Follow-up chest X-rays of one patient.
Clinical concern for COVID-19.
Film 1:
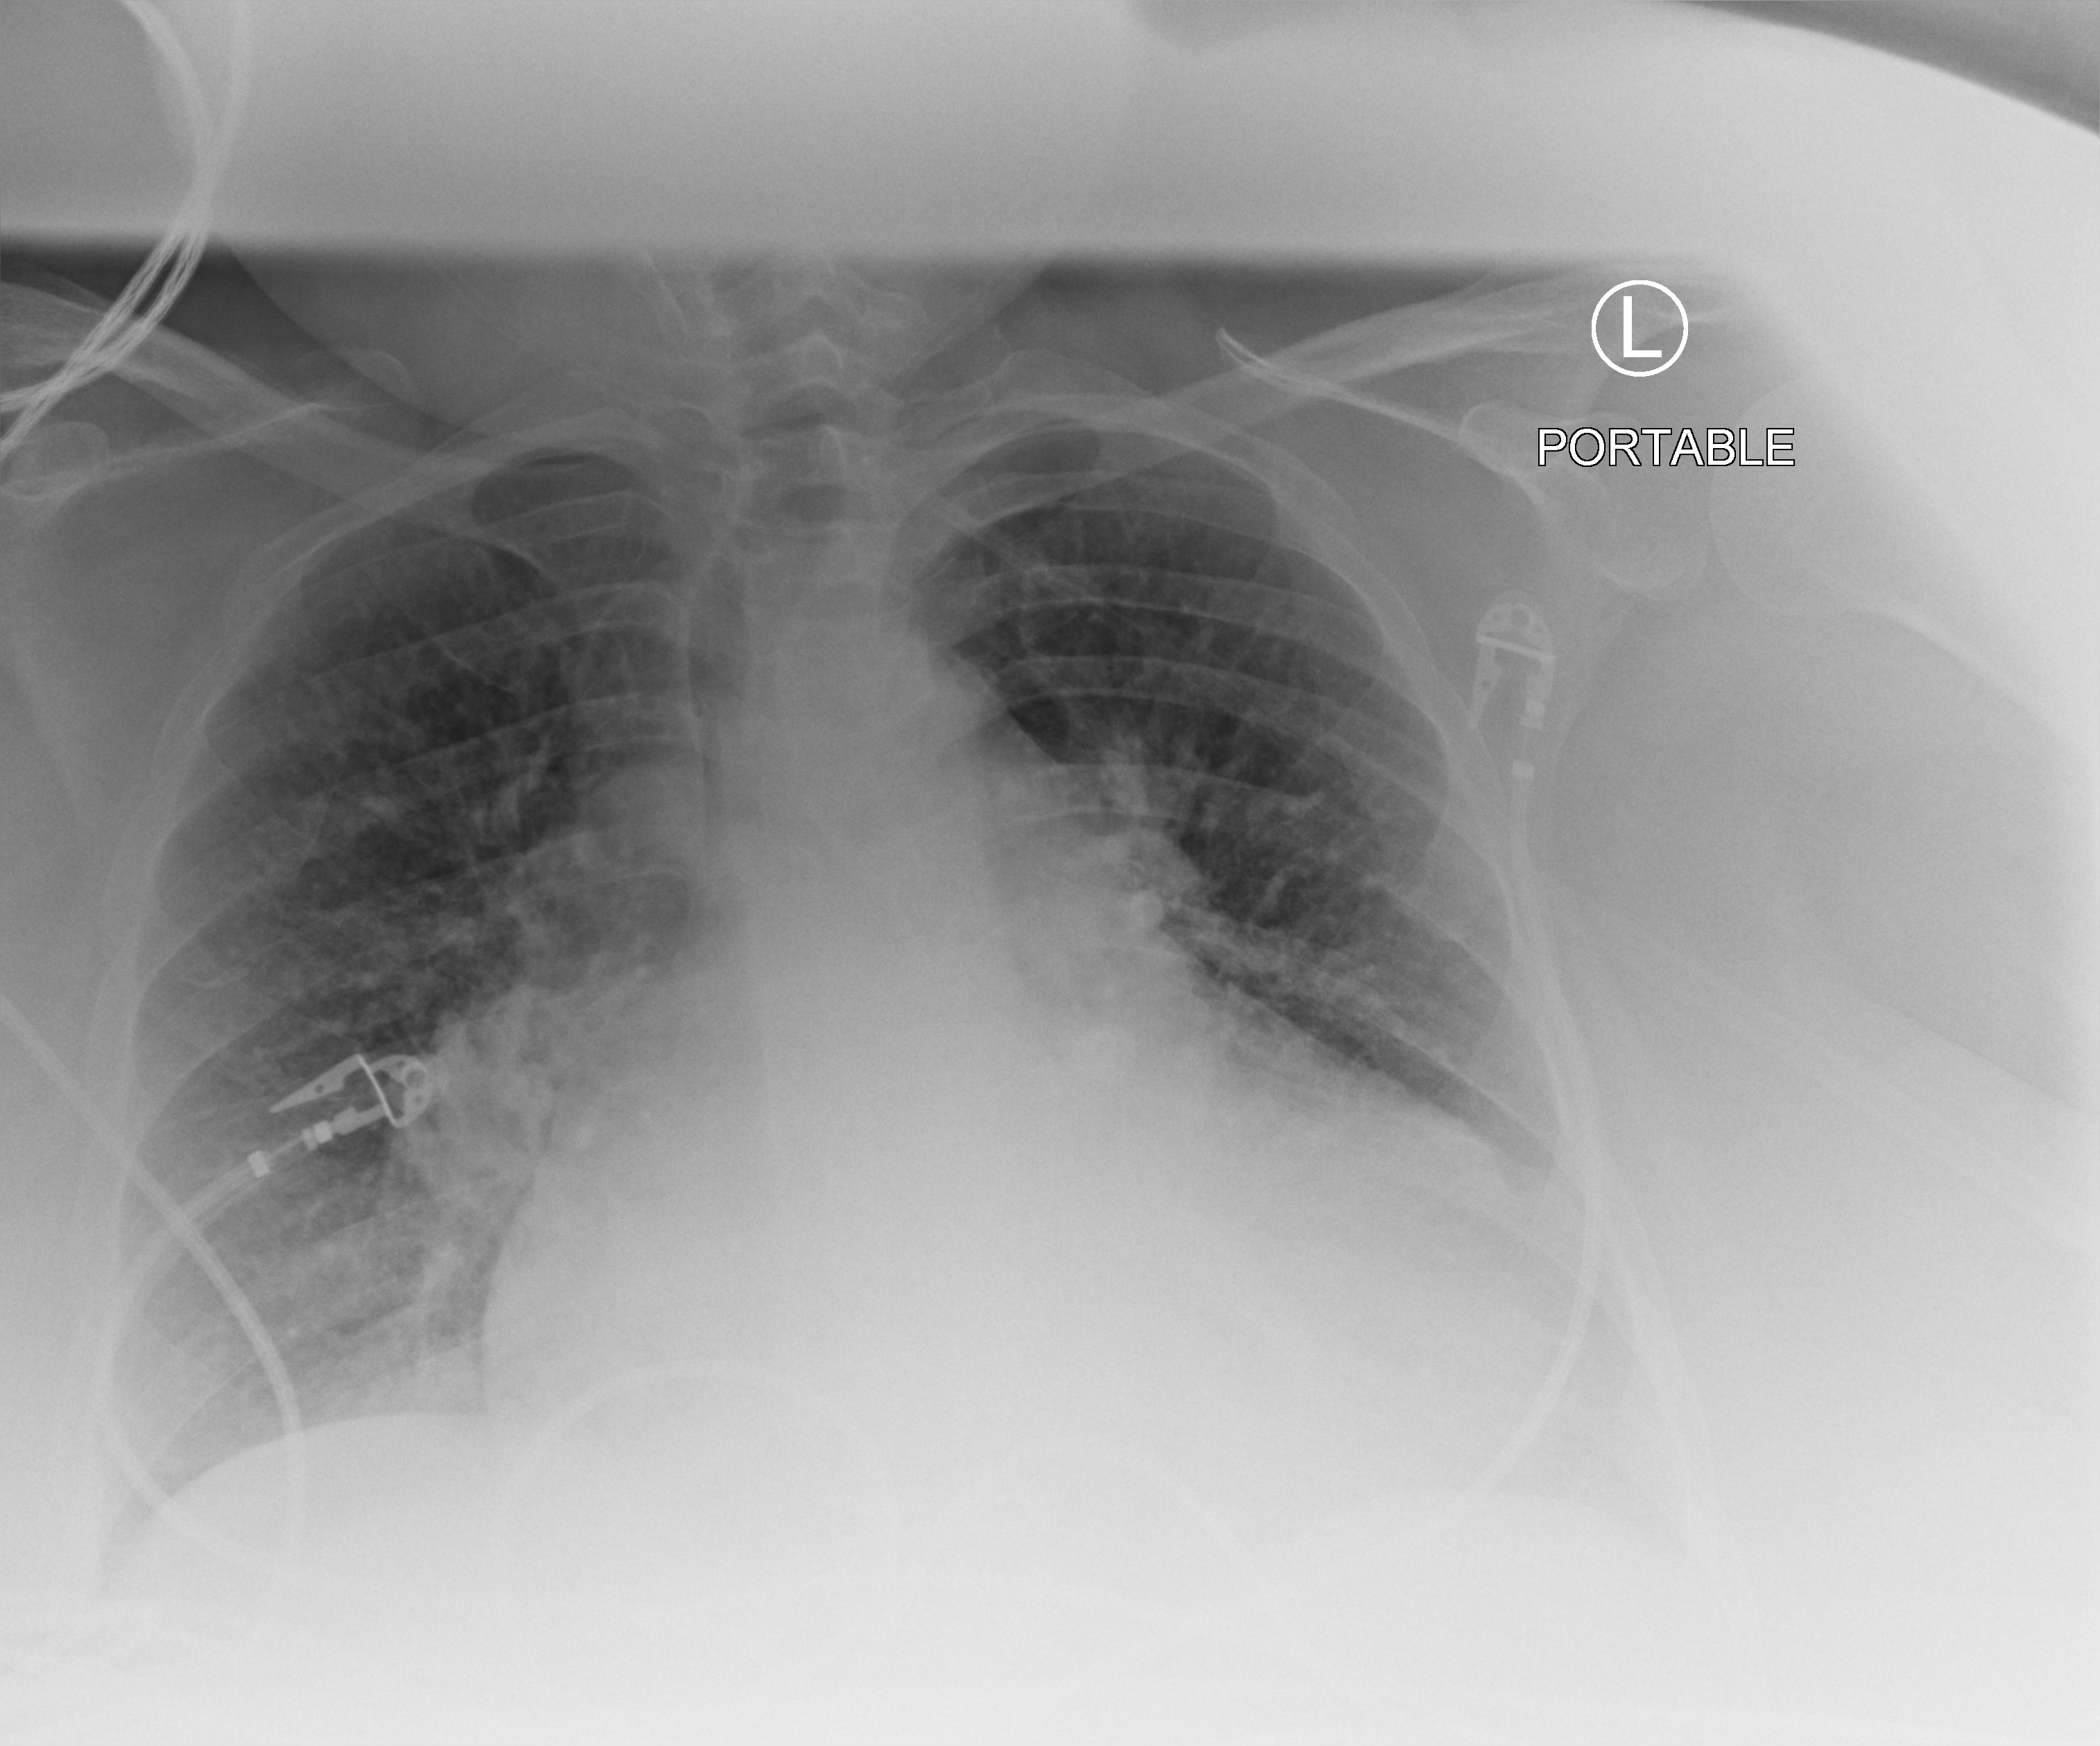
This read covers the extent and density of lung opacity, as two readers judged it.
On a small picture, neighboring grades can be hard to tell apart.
Right lung: one reader saw mixed opacity, mostly consolidation, involving 25–50%; the other saw ground-glass opacity, involving under 25%. Left lung: clear.
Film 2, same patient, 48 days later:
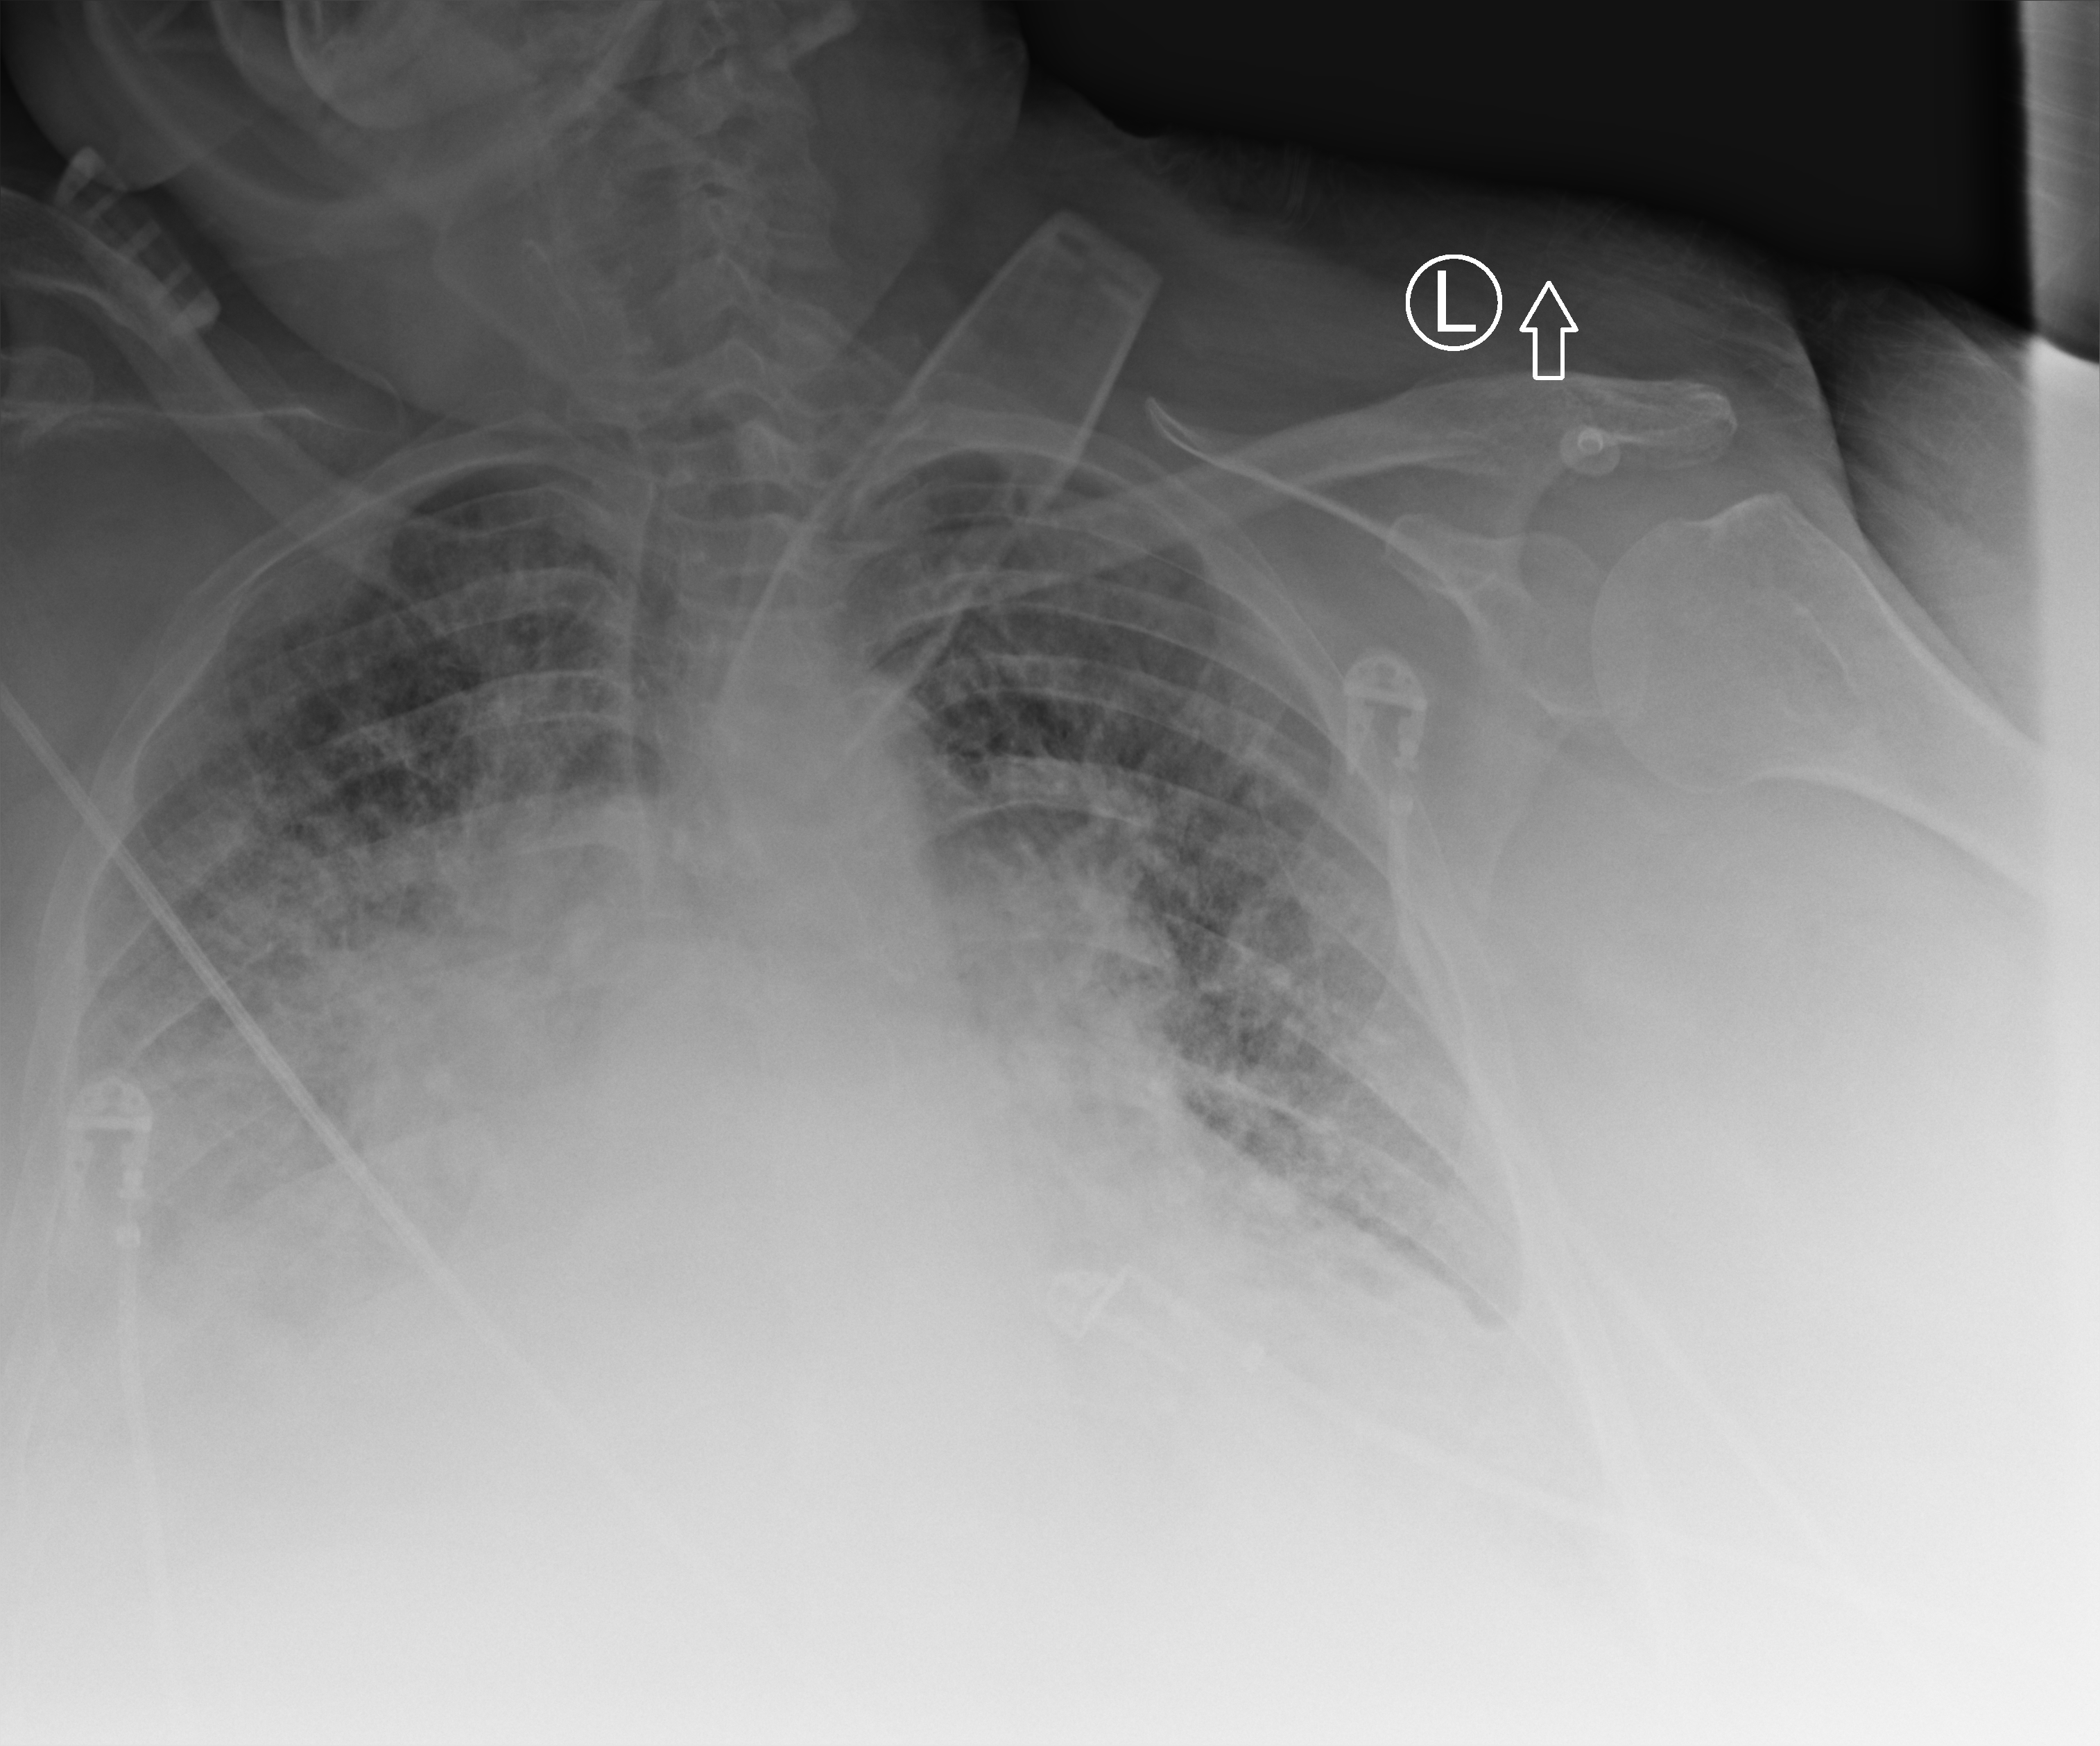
Right lung: mixed opacity, mostly consolidation, involving 51–100% (readers differ). Left lung: one reader saw mixed opacity, mostly consolidation, involving 51–75%; the other saw mixed opacity, mostly ground-glass, involving 25–50%.
From the first film to the last, mean total extent rose from 1.5 to 6 of 8.